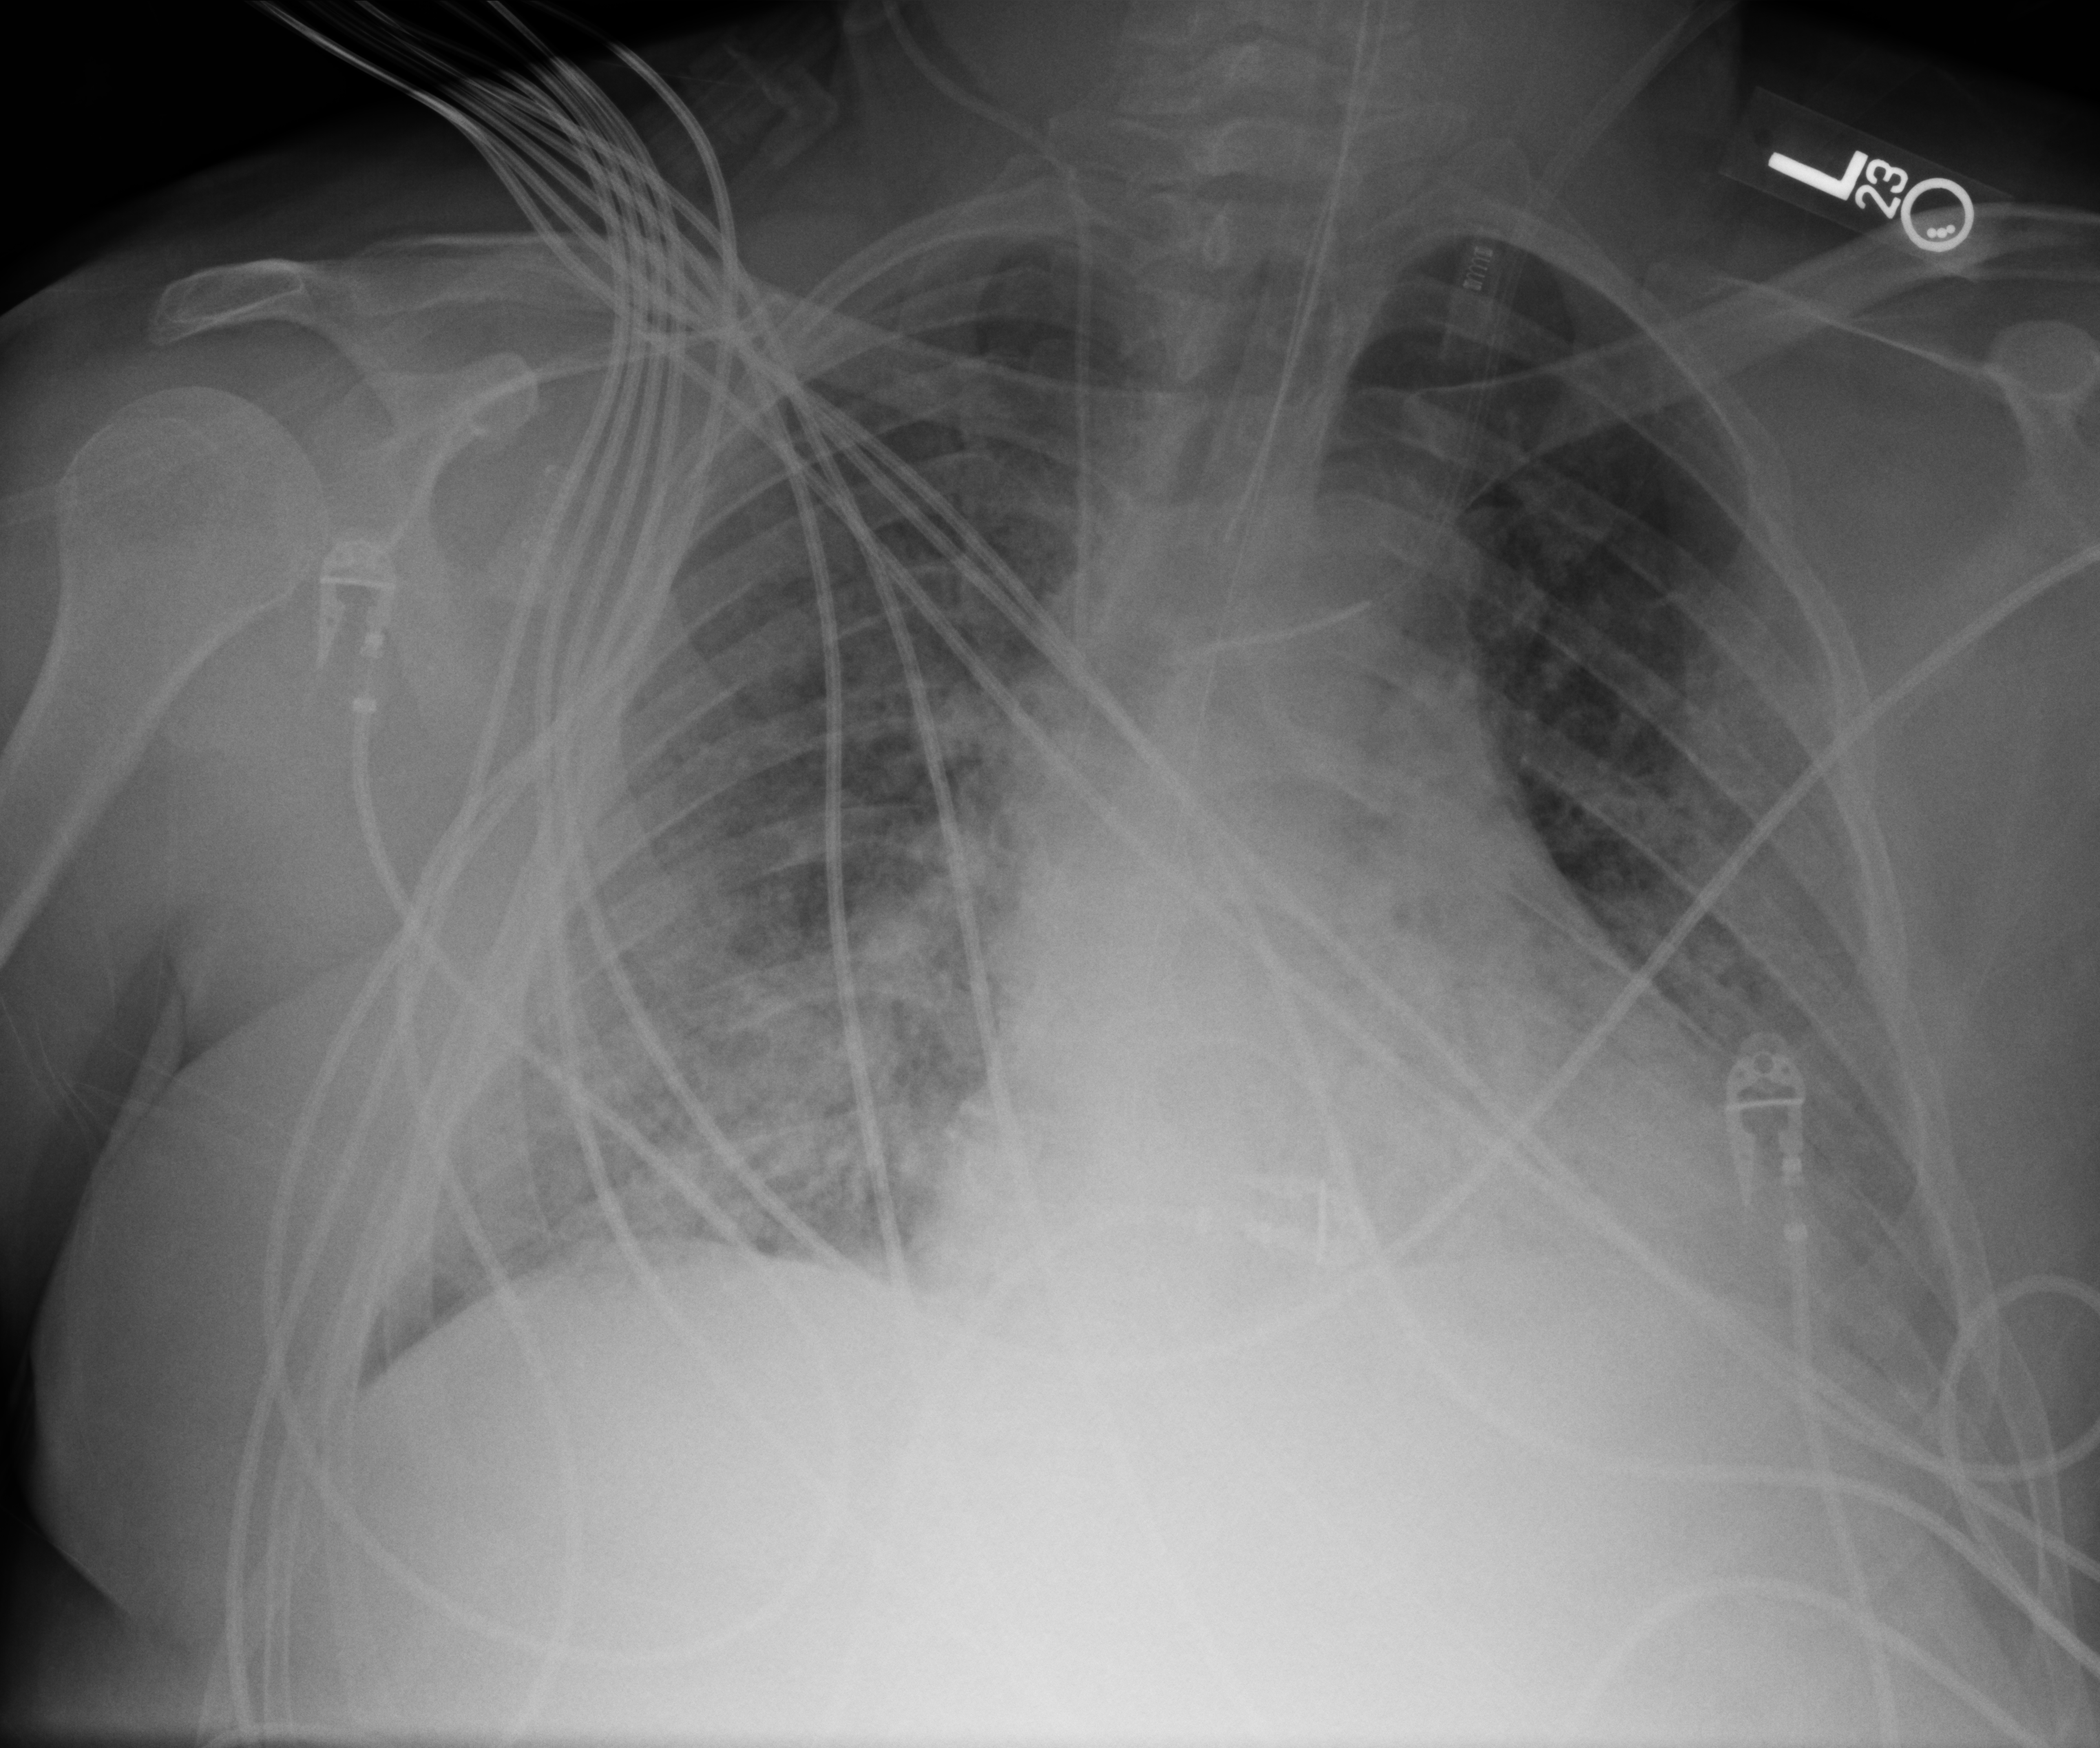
Frontal chest film.
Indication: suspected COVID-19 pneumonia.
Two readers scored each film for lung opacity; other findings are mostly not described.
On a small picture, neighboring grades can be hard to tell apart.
Right lung: mixed opacity, mostly ground-glass, involving 51–75%. Left lung: mixed opacity, mostly ground-glass, involving 51–75%.